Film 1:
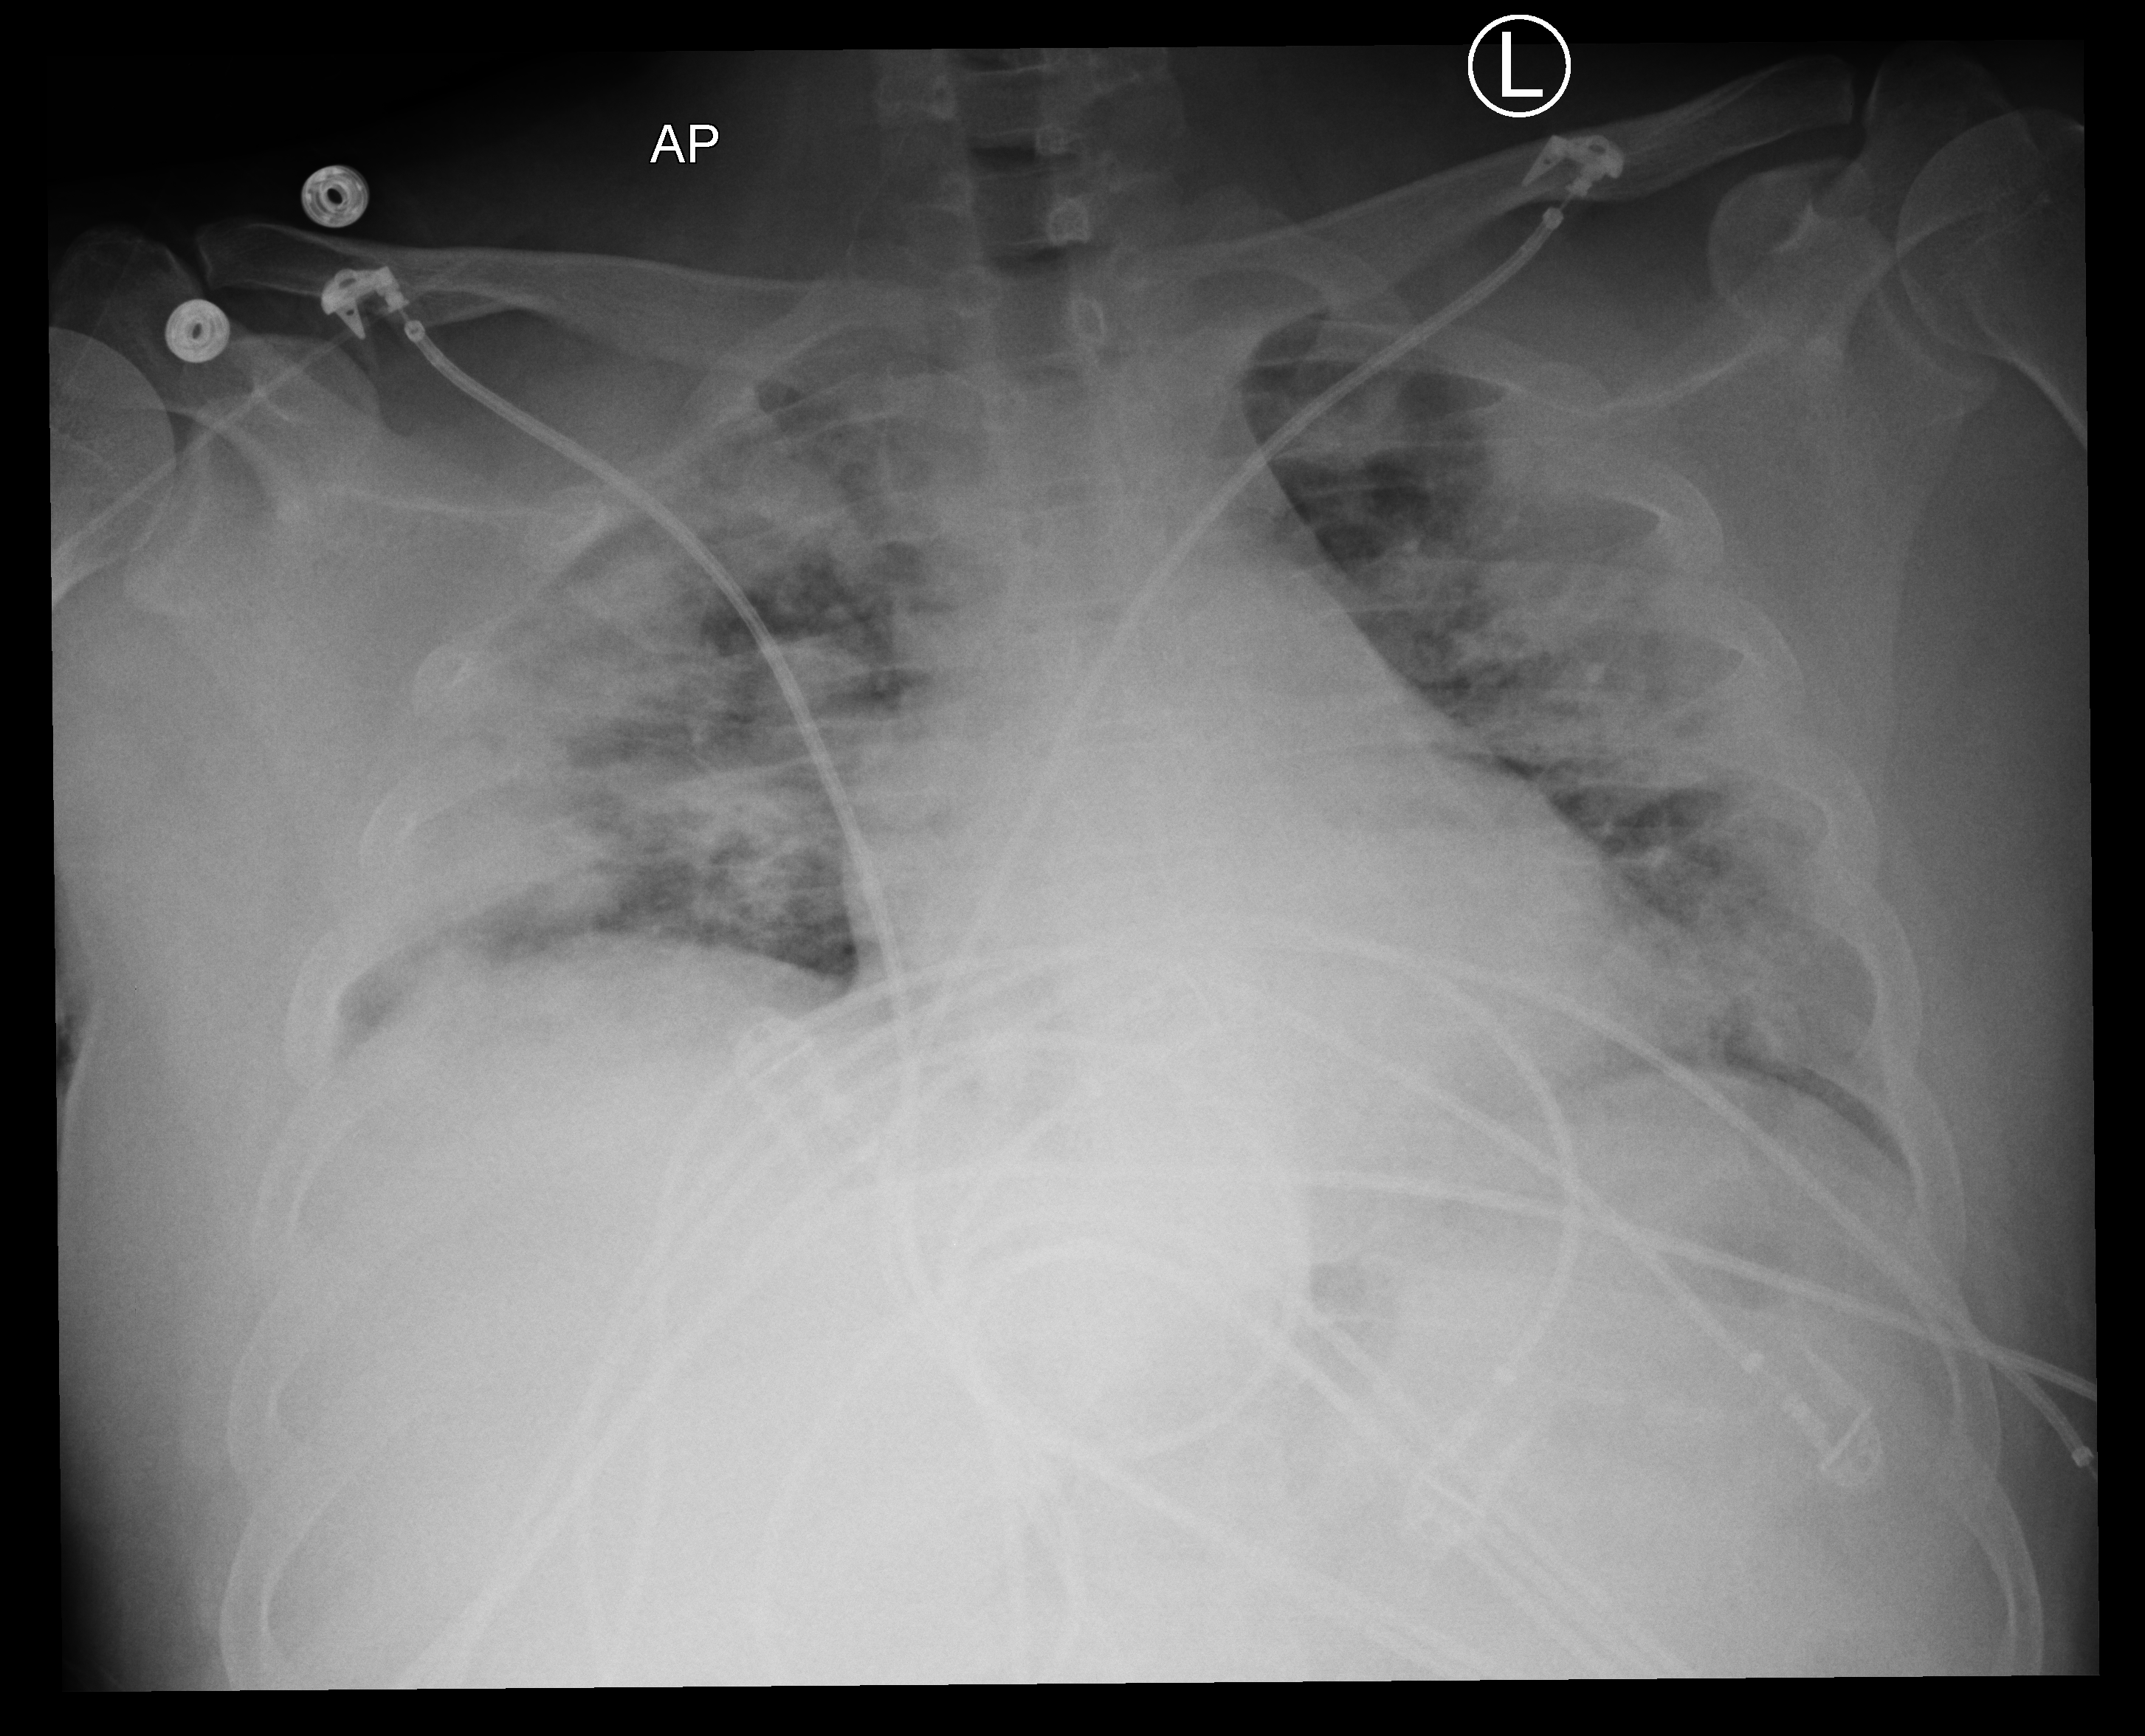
Chest X-ray, frontal view.
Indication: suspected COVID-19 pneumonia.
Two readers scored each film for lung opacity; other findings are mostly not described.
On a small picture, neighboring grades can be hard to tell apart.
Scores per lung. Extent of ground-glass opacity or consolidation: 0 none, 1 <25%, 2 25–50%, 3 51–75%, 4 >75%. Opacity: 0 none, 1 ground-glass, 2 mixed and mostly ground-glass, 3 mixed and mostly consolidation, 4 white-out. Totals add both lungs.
Reader 1: extent right 4, left 4 (total 8); opacity right 3, left 3 (total 6).
Reader 2: extent right 4, left 4 (total 8); opacity right 3, left 3 (total 6).
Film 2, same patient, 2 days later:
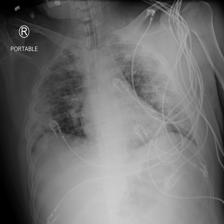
Reader 1: extent right 4, left 4 (total 8); opacity right 3, left 3 (total 6).
Reader 2: extent right 4, left 4 (total 8); opacity right 3, left 3 (total 6).
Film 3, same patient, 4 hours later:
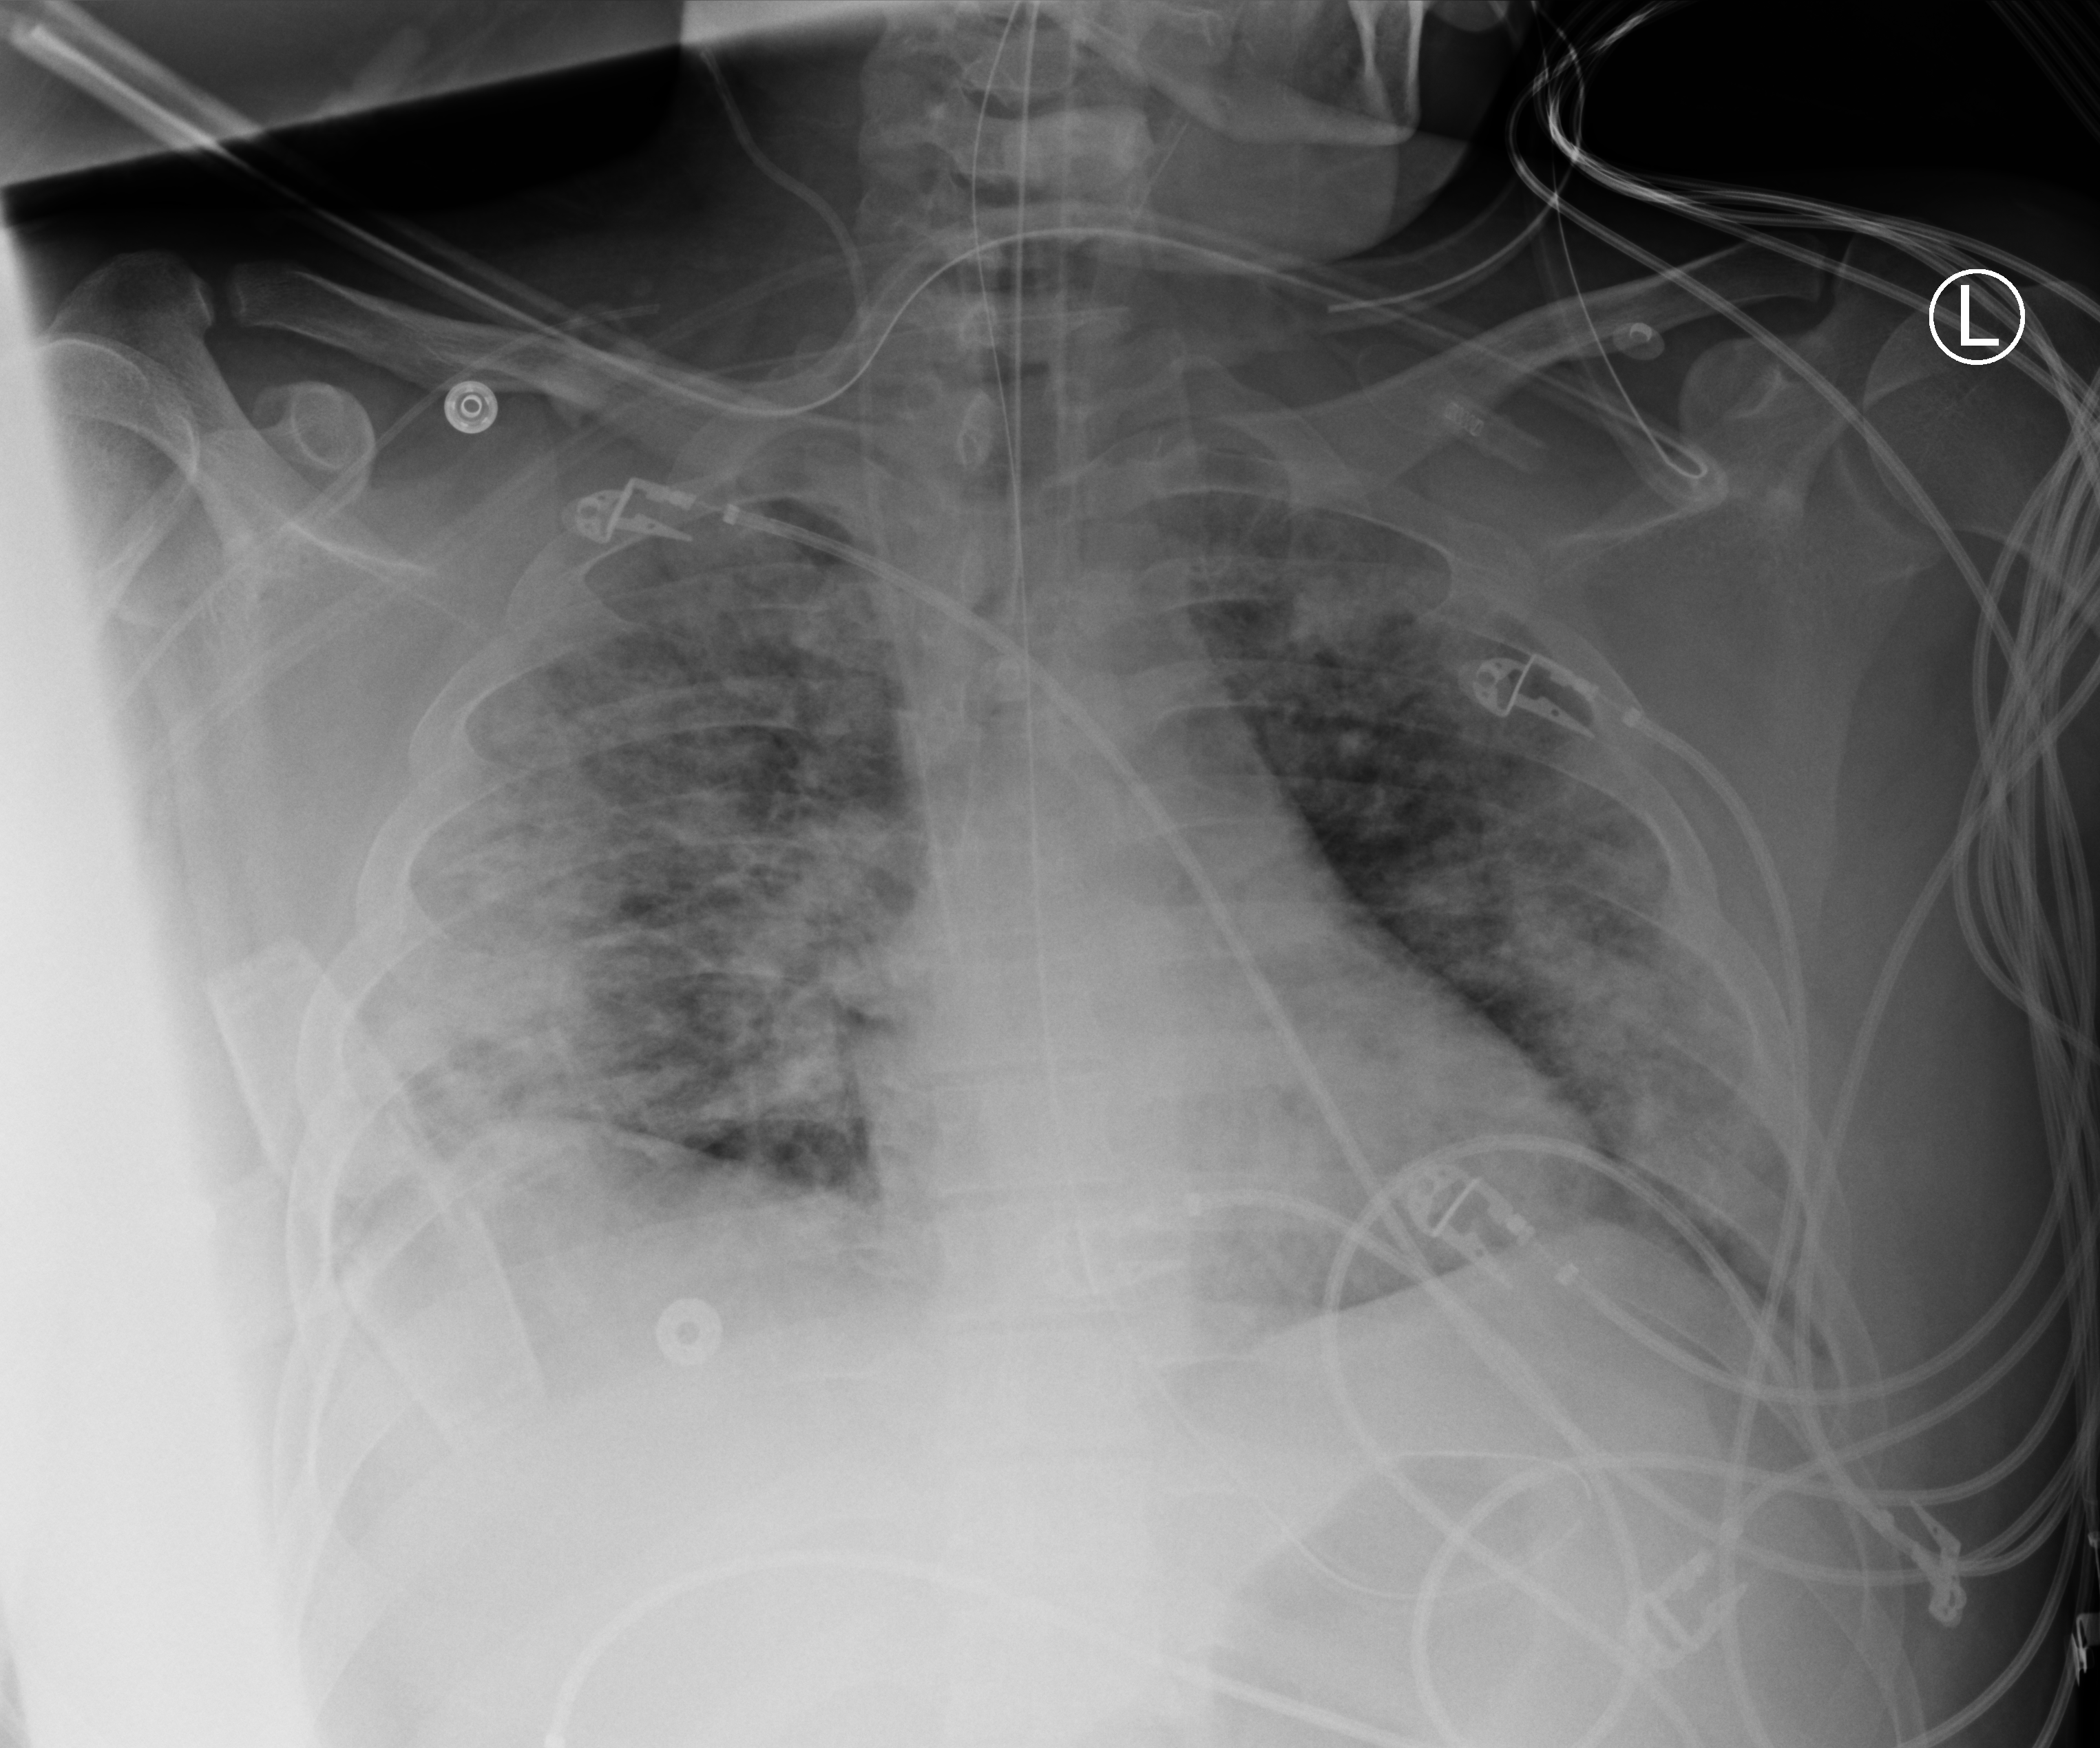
Reader 1: extent right 4, left 4 (total 8); opacity right 3, left 3 (total 6).
Reader 2: extent right 4, left 4 (total 8); opacity right 3, left 3 (total 6).
The first and last films have the same mean total extent, 8 of 8.